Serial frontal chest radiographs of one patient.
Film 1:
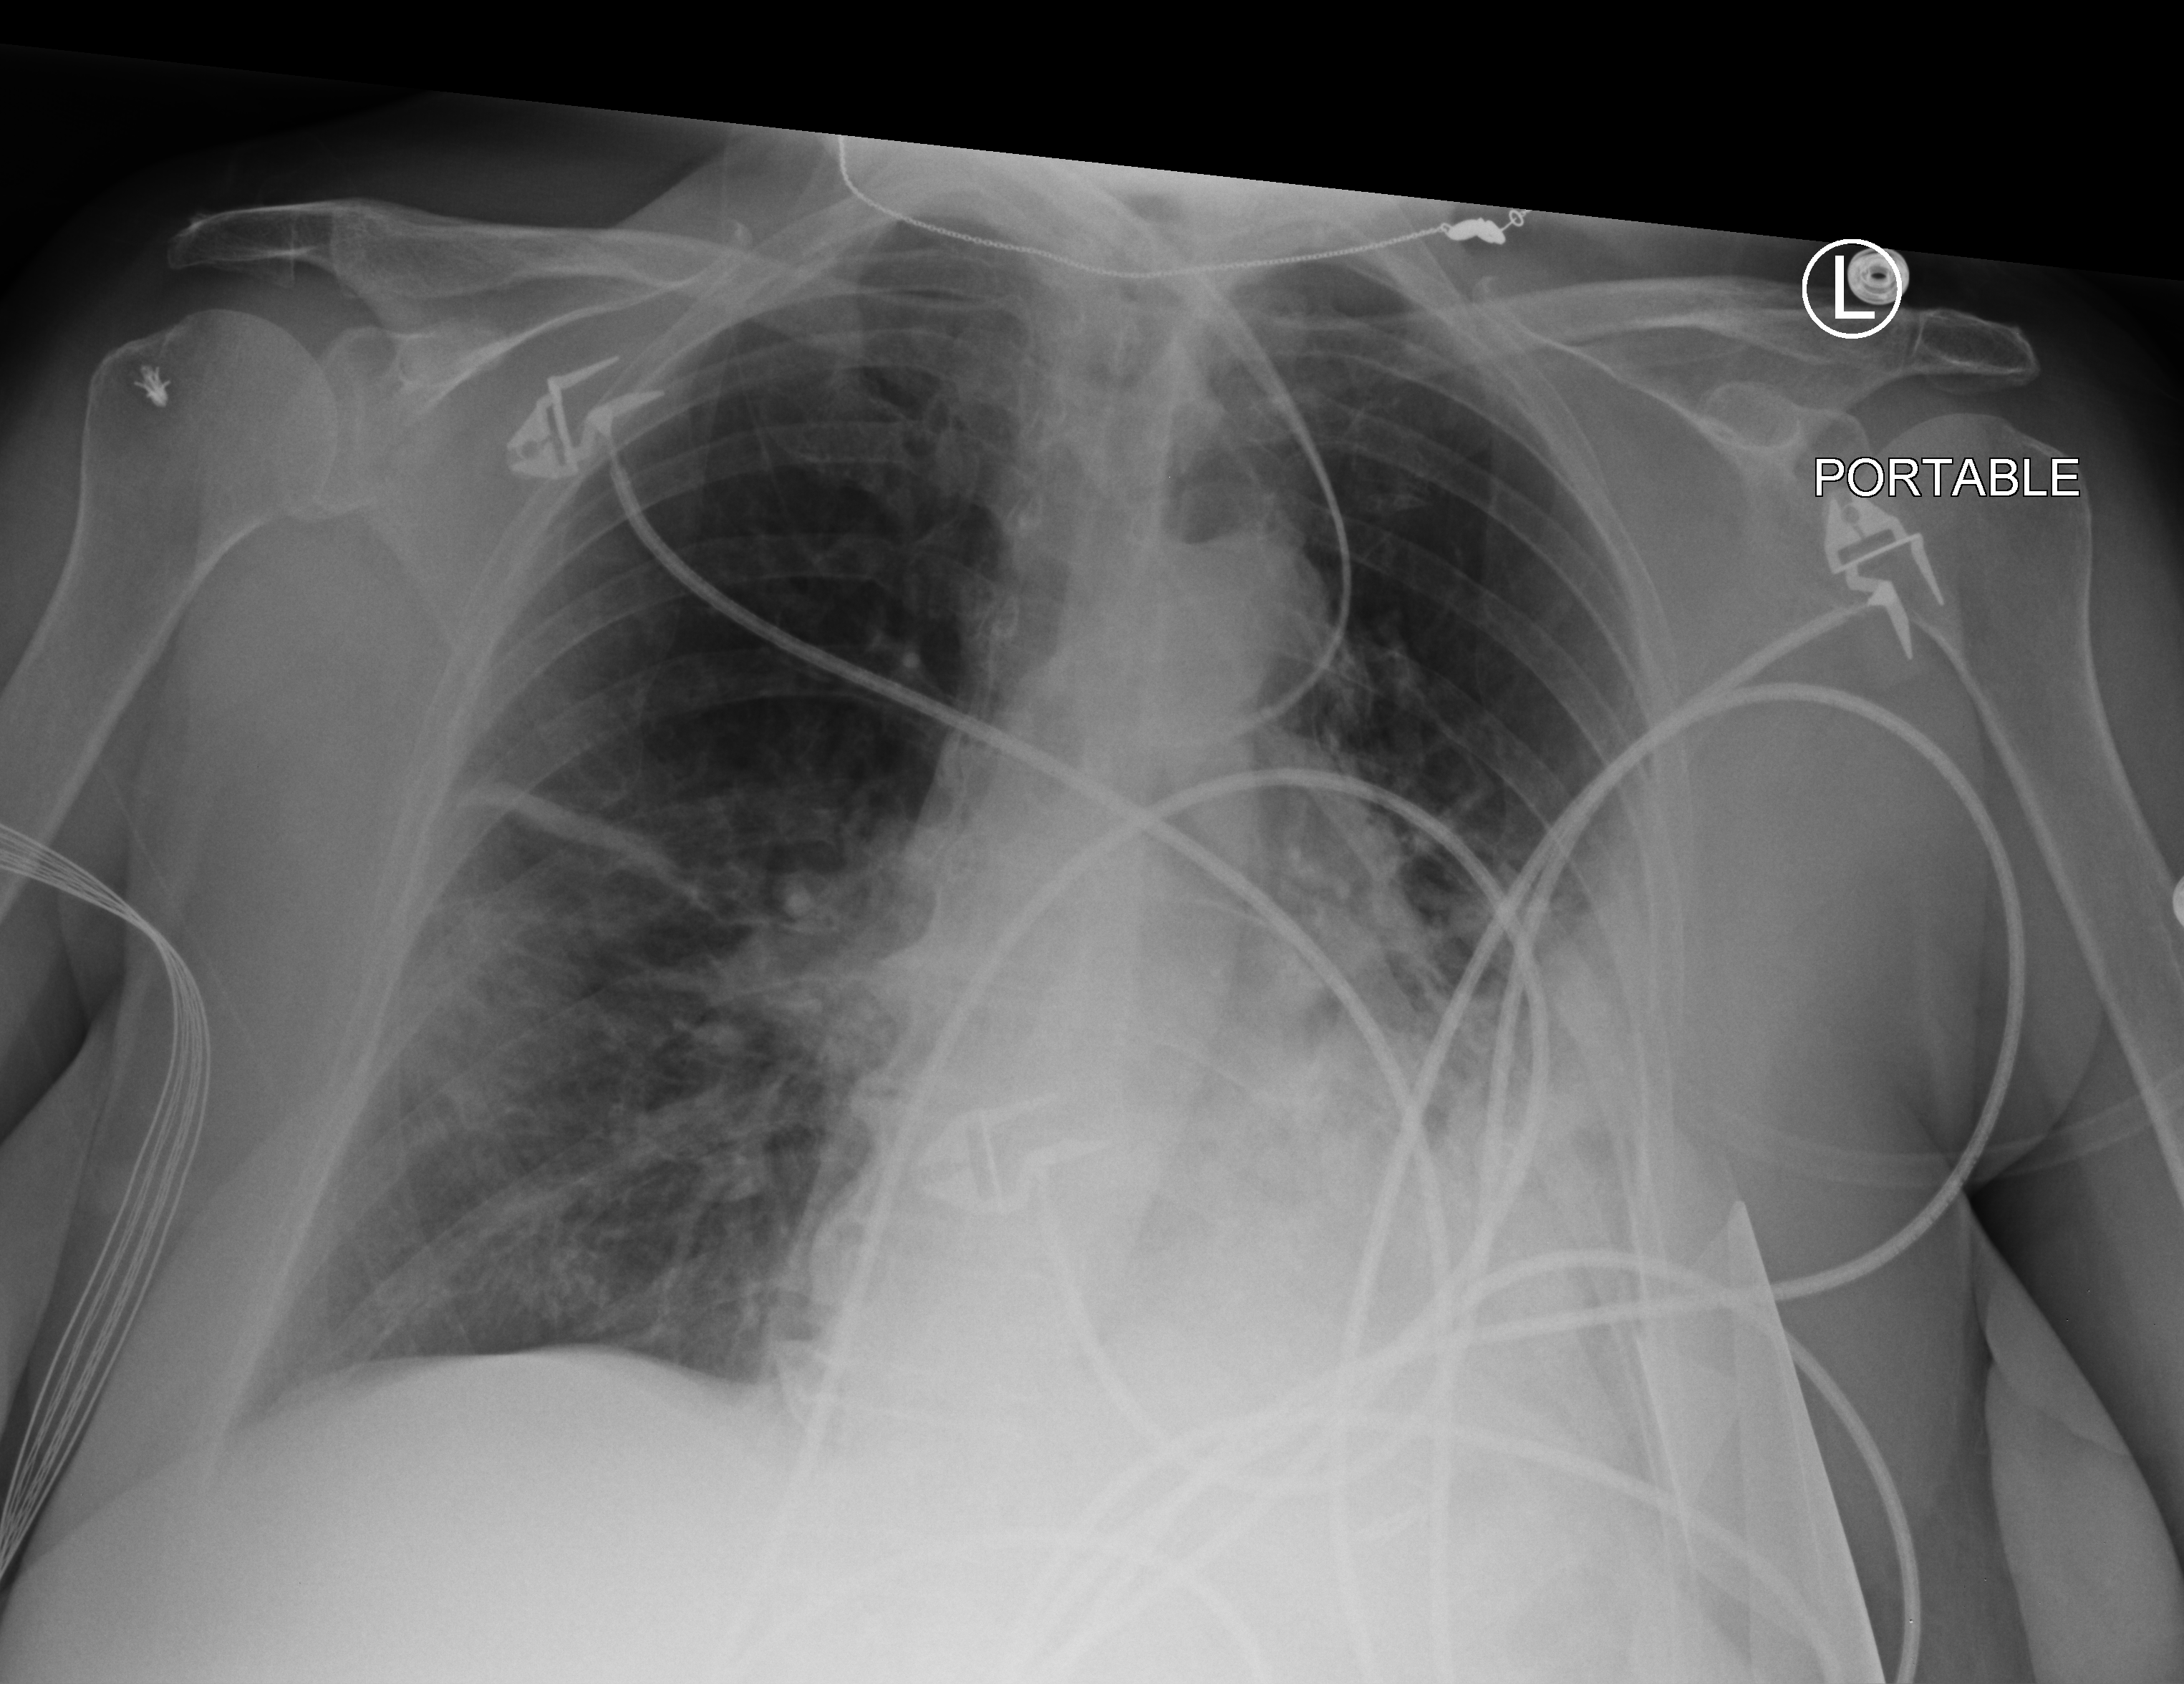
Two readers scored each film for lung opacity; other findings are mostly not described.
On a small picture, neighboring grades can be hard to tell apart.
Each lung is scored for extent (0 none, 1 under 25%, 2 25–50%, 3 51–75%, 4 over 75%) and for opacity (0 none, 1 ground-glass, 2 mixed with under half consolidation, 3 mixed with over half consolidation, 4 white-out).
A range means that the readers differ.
Right lung extent 2–3, opacity 1; left lung extent 3, opacity 3–4. Mean totals: extent 5.5 of 8, opacity 4.5 of 8.
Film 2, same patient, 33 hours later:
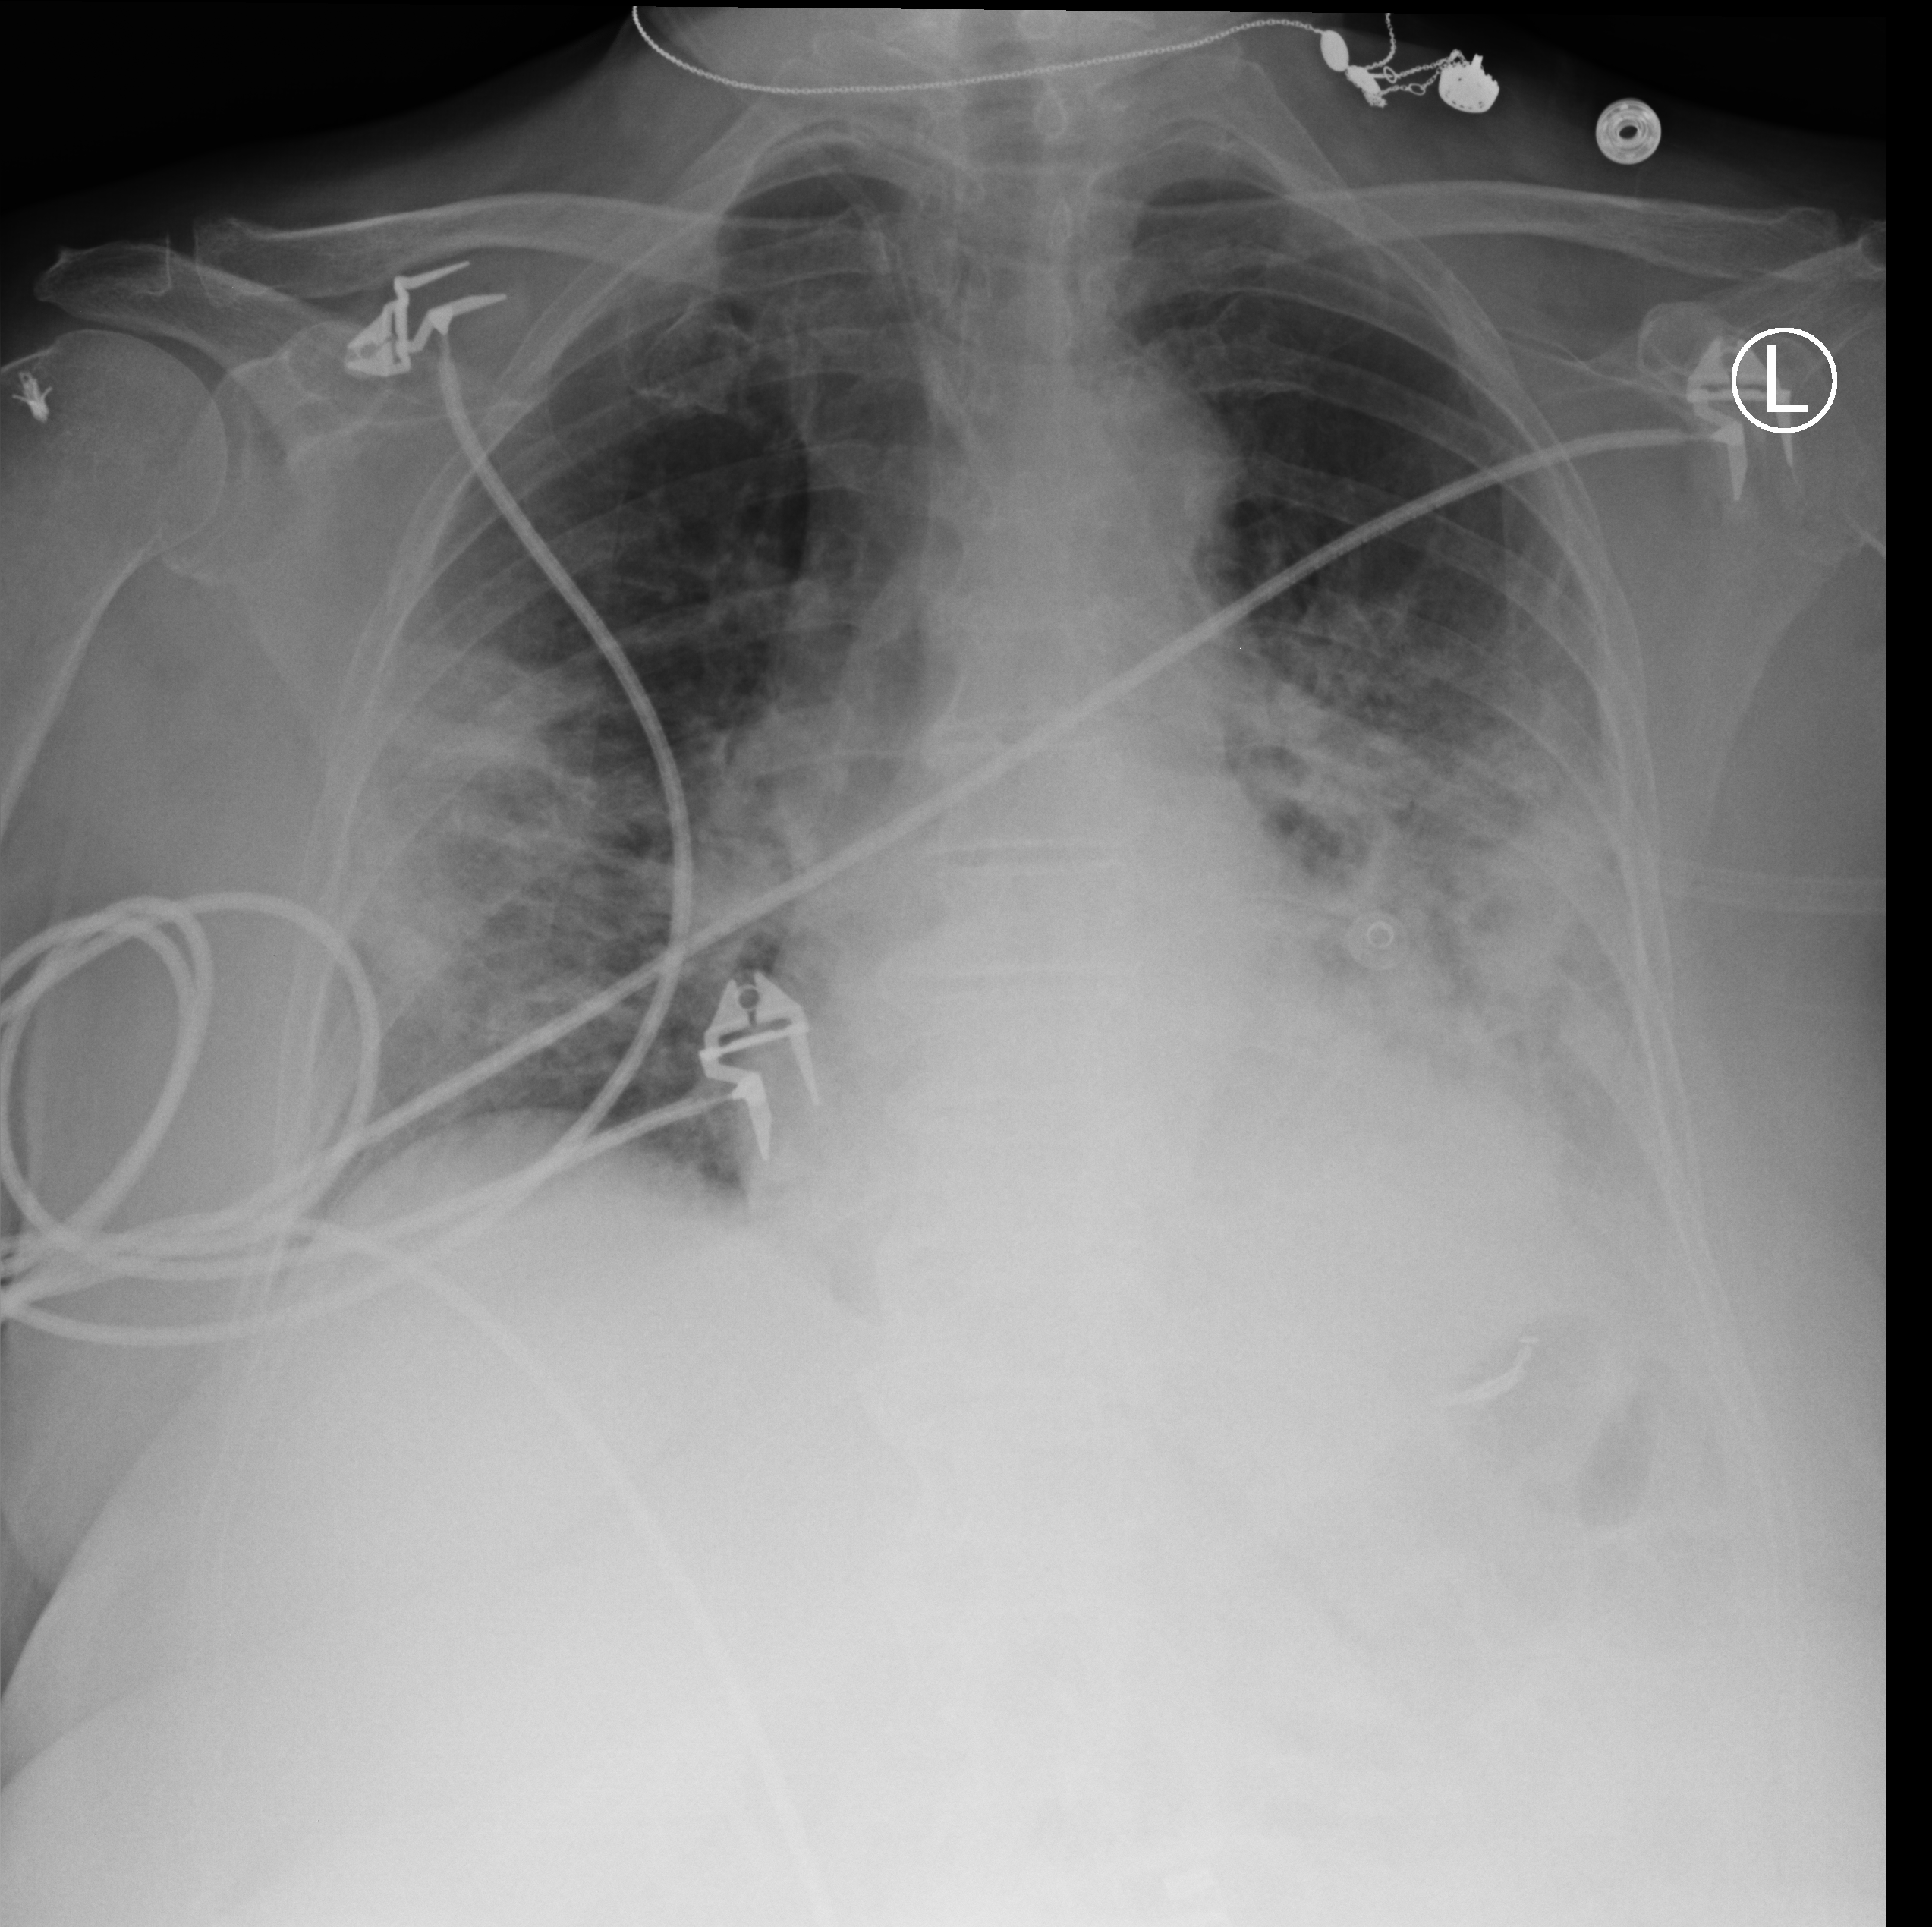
Right lung extent 2–3, opacity 2; left lung extent 3, opacity 3–4. Mean totals: extent 5.5 of 8, opacity 5.5 of 8.
The first and last films have the same mean total extent, 5.5 of 8.